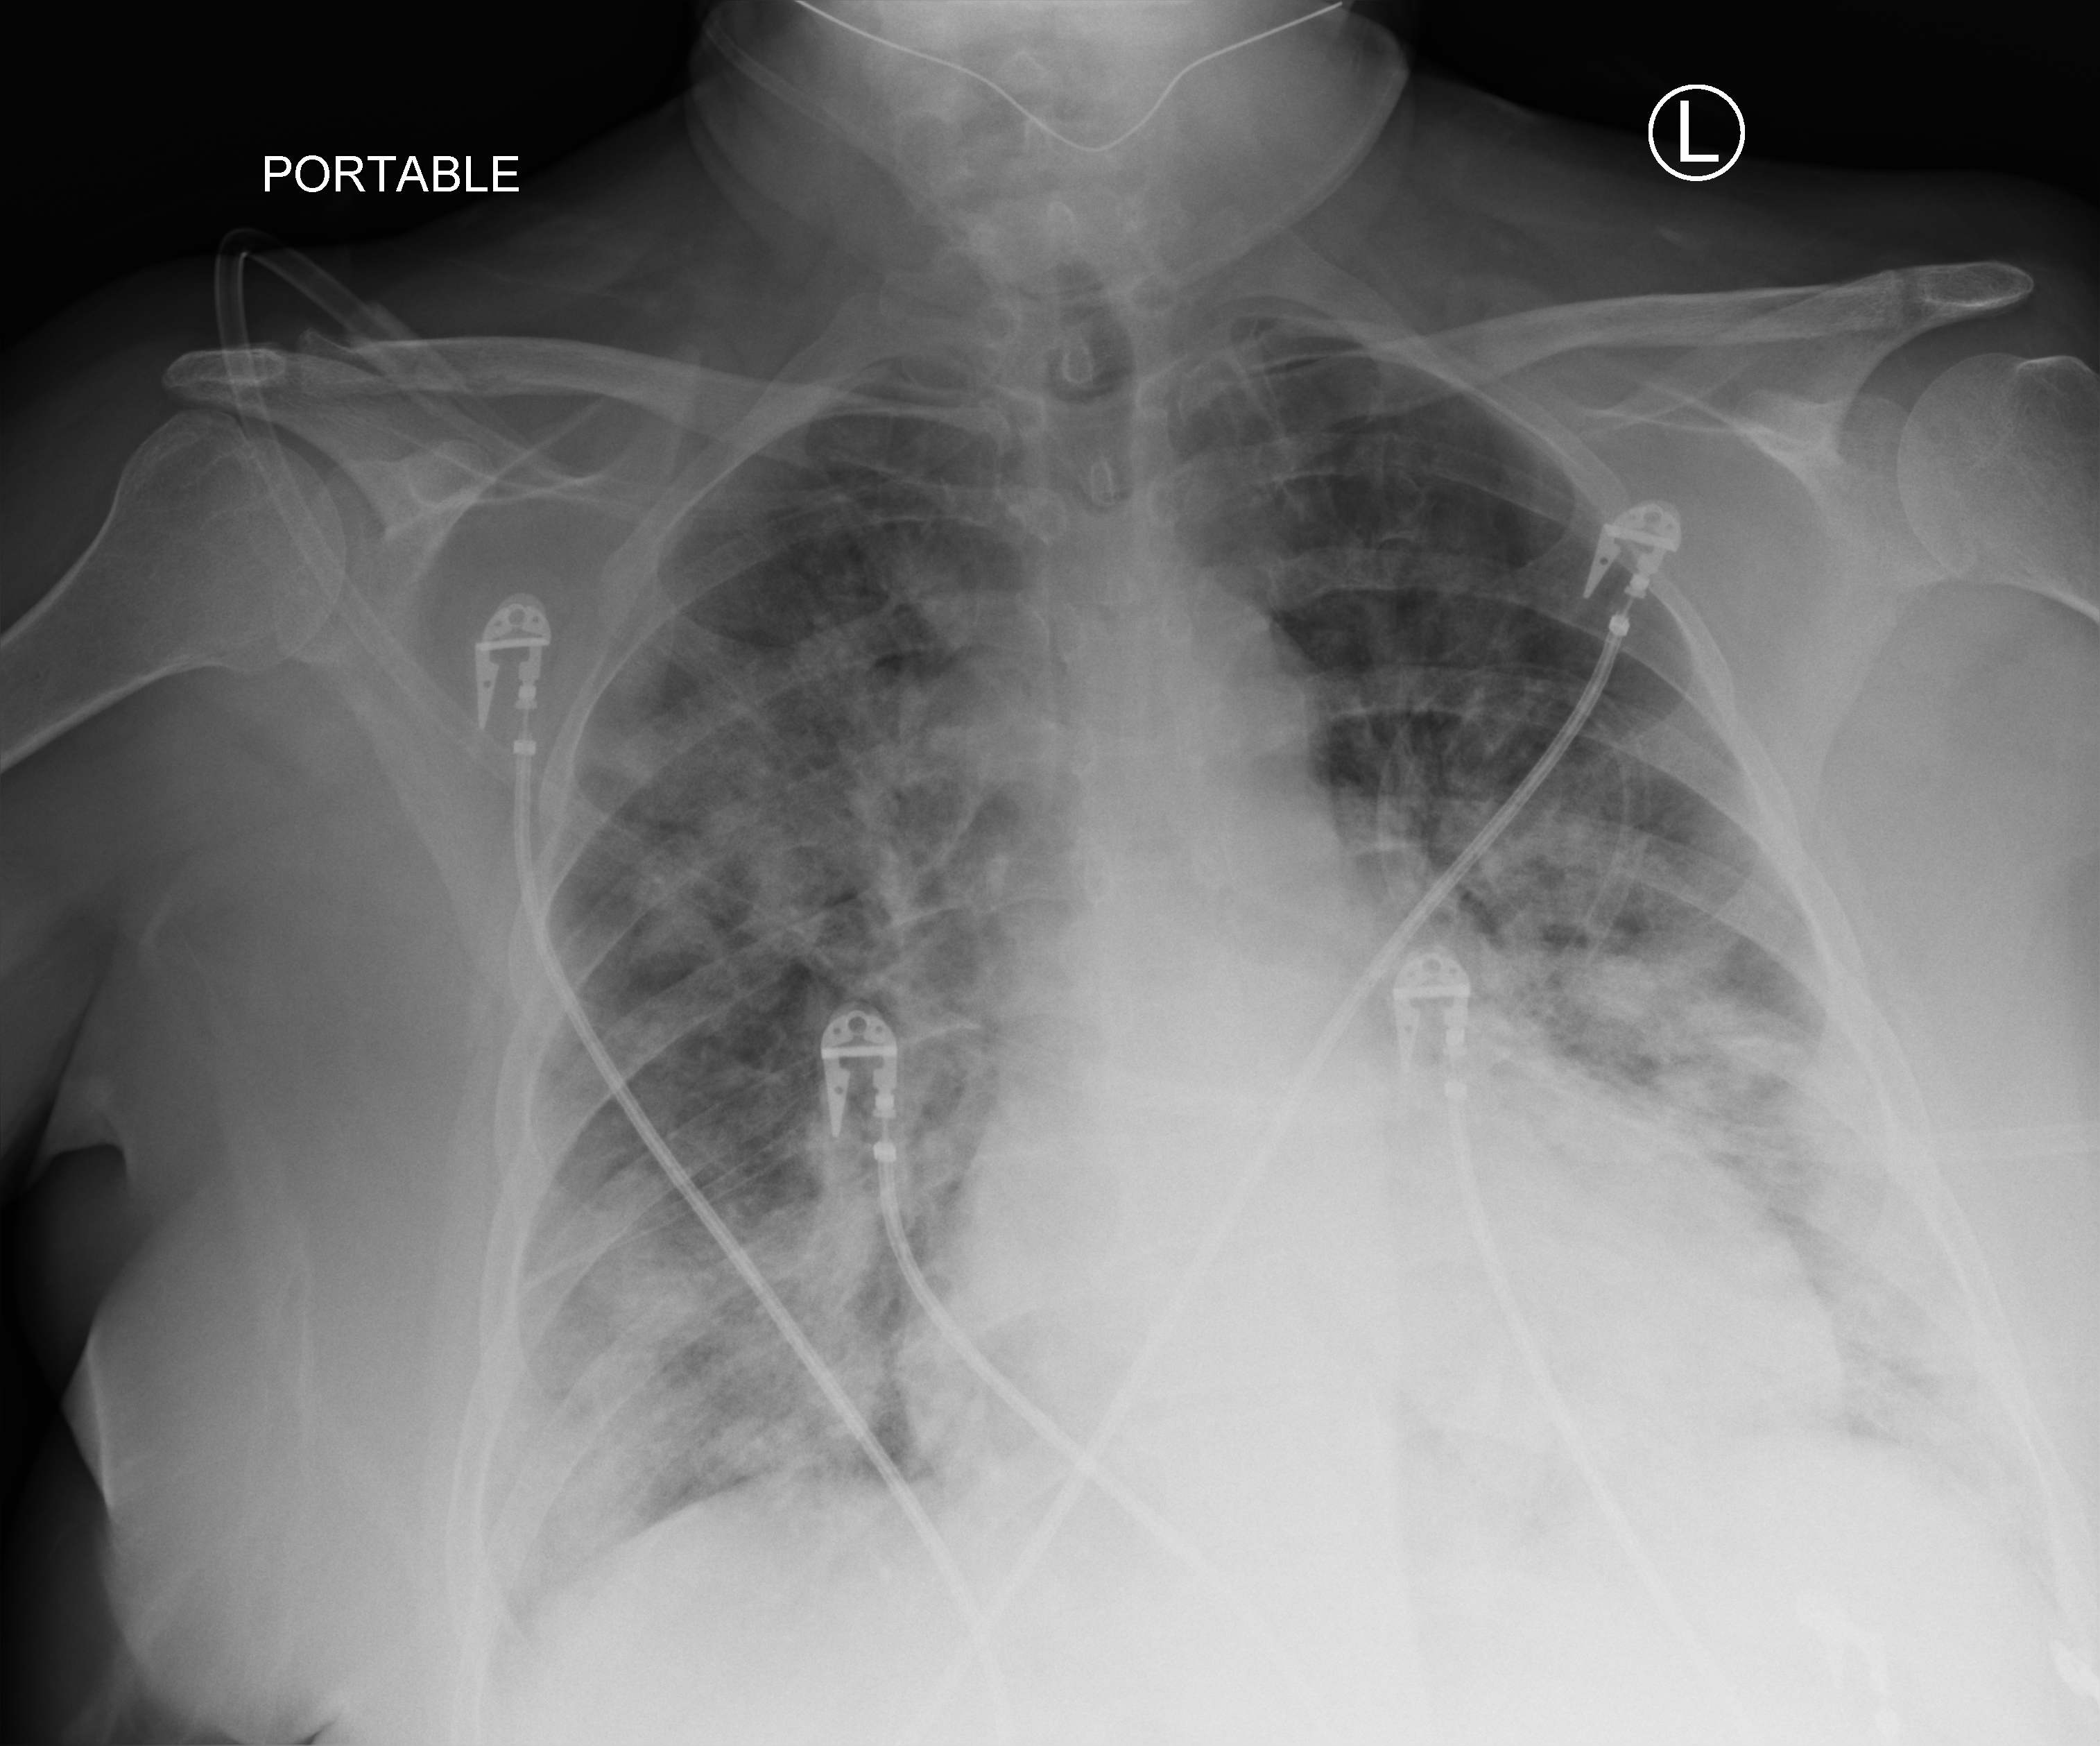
Frontal chest film.
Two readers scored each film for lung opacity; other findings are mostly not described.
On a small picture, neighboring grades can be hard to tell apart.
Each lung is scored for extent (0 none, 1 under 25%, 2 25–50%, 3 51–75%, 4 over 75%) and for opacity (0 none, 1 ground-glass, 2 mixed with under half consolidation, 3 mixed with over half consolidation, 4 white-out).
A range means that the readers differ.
Right lung extent 3–4, opacity 3; left lung extent 3, opacity 3. Mean totals: extent 6.5 of 8, opacity 6 of 8.